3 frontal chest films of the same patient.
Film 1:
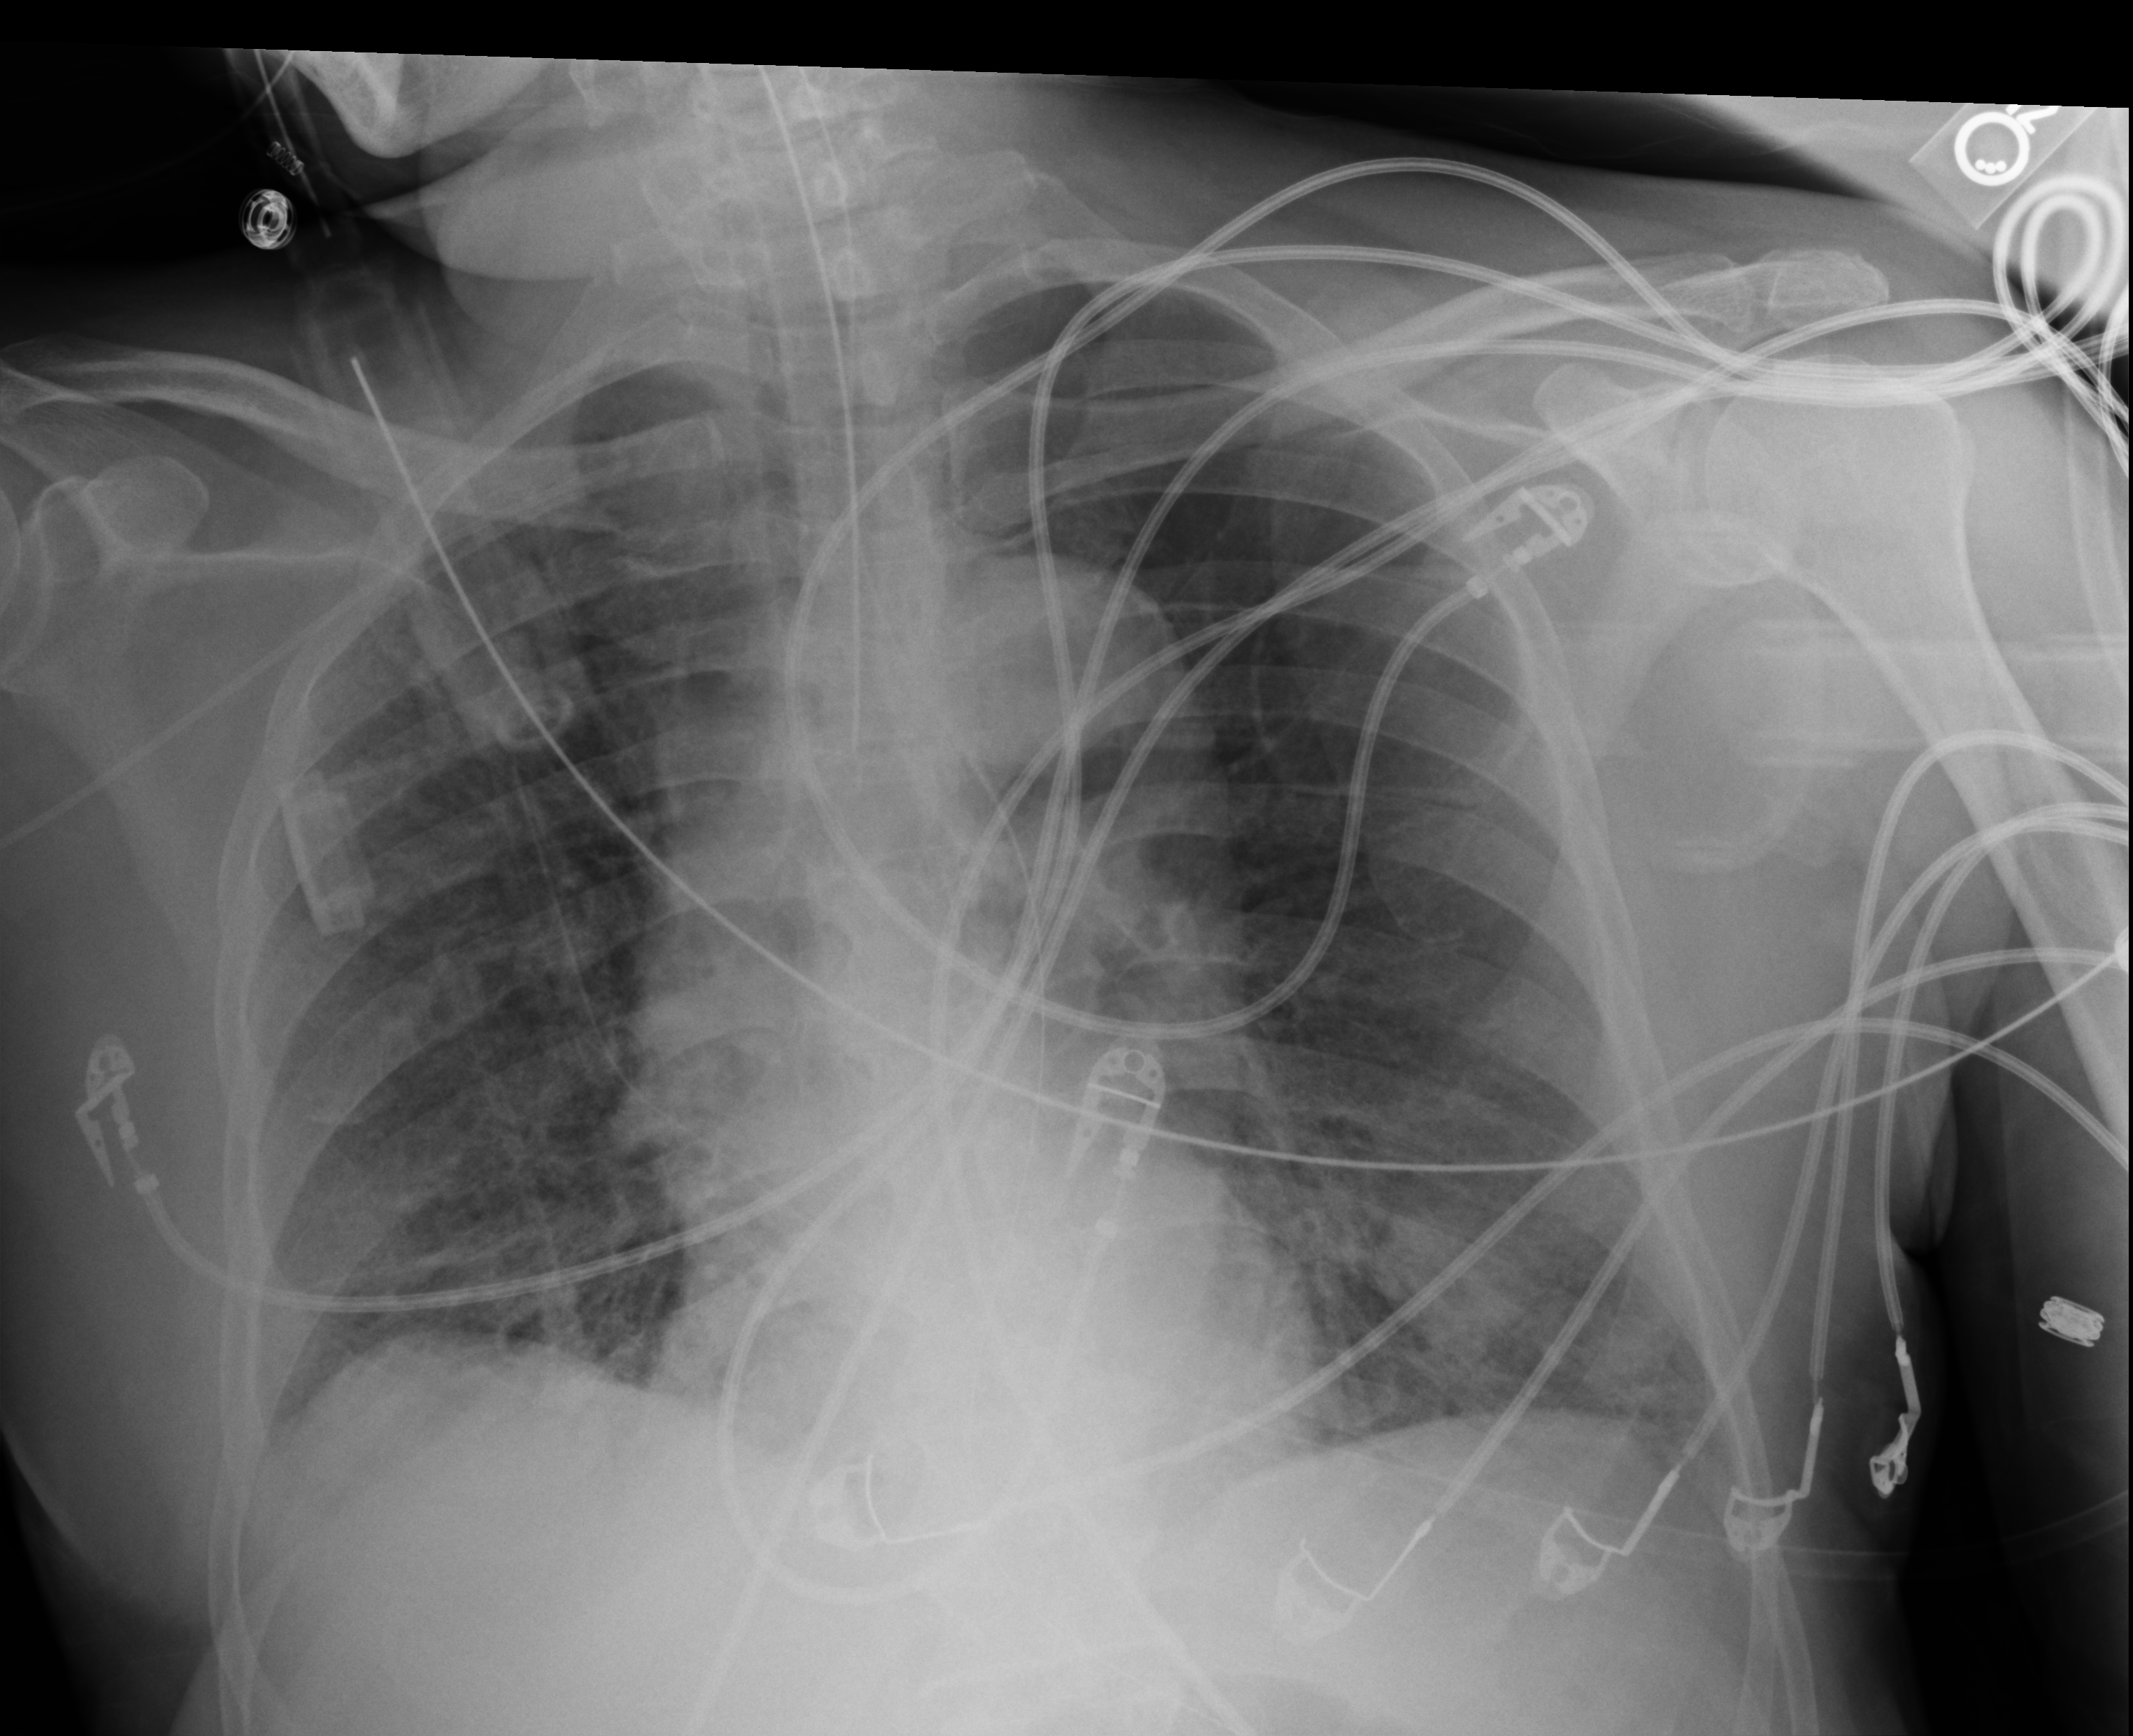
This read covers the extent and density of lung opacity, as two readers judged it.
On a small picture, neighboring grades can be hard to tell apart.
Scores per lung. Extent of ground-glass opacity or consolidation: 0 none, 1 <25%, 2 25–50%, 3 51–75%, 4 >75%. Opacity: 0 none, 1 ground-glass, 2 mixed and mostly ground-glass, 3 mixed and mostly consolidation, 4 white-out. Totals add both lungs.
{"reads": [{"right_extent": 2, "right_opacity": 1, "left_extent": 1, "left_opacity": 1}, {"right_extent": 2, "right_opacity": 1, "left_extent": 1, "left_opacity": 2}]}
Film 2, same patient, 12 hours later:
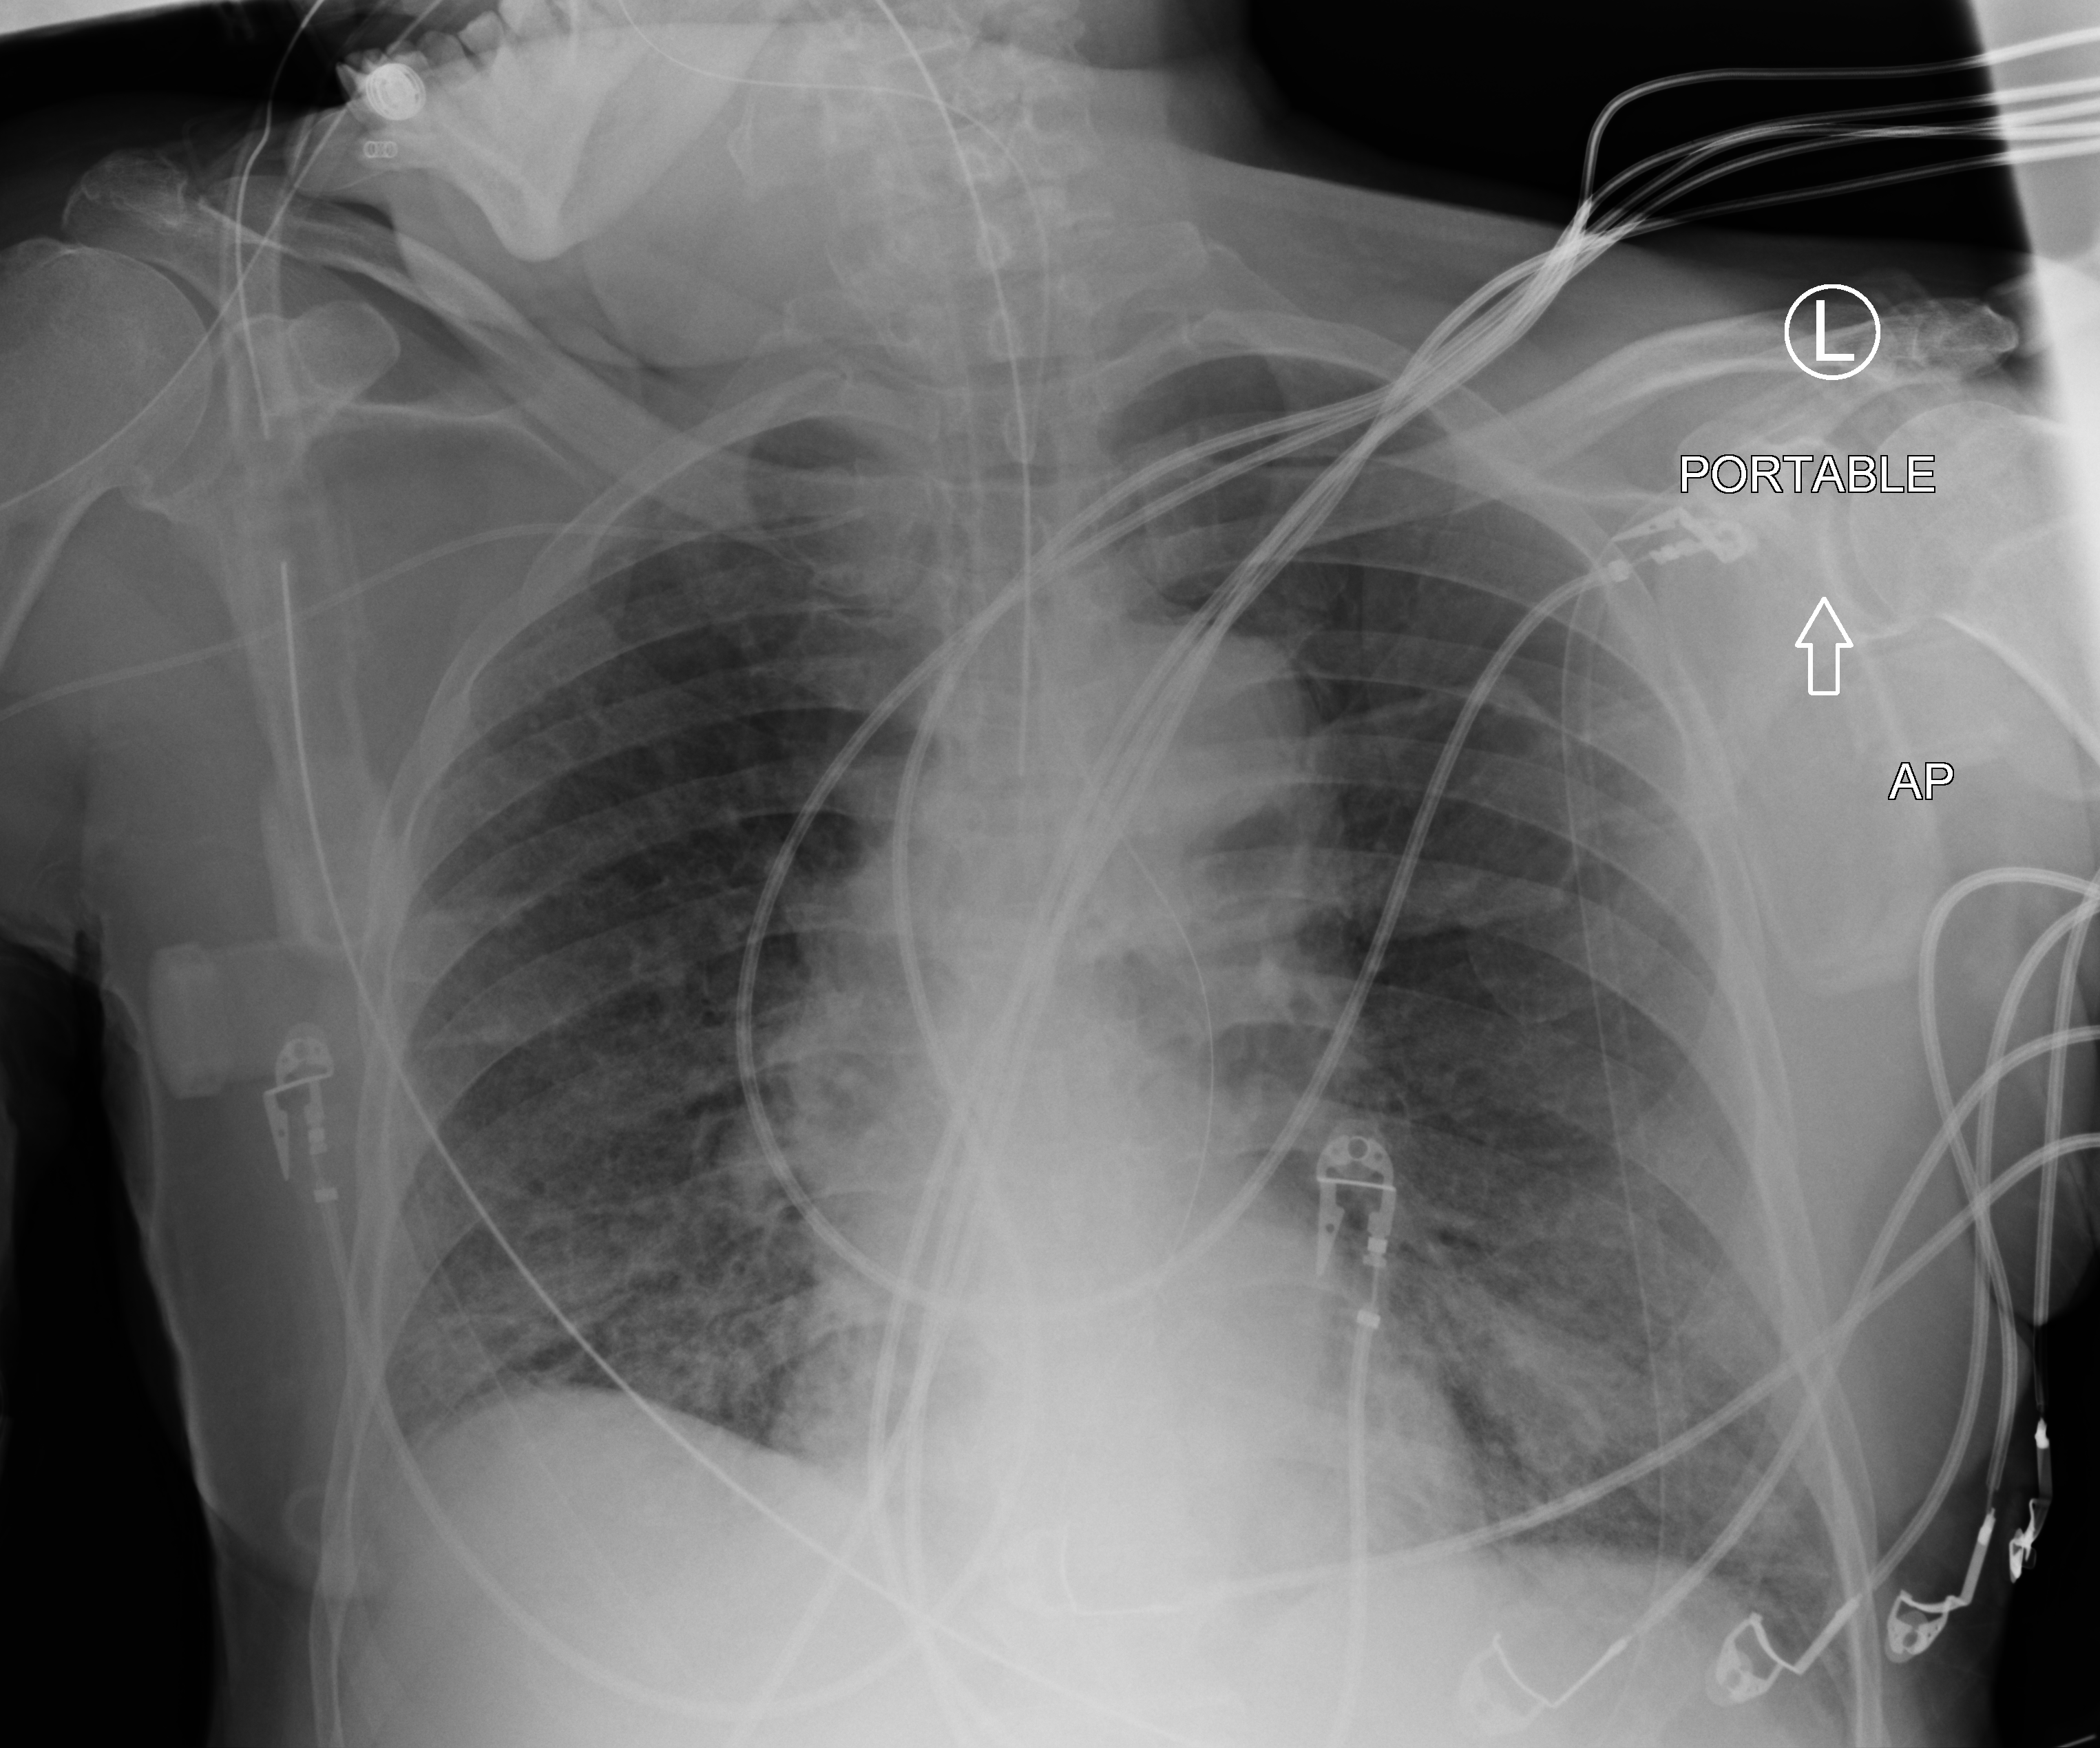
{"reads": [{"right_extent": 1, "right_opacity": 1, "left_extent": 1, "left_opacity": 1}, {"right_extent": 2, "right_opacity": 1, "left_extent": 1, "left_opacity": 2}]}
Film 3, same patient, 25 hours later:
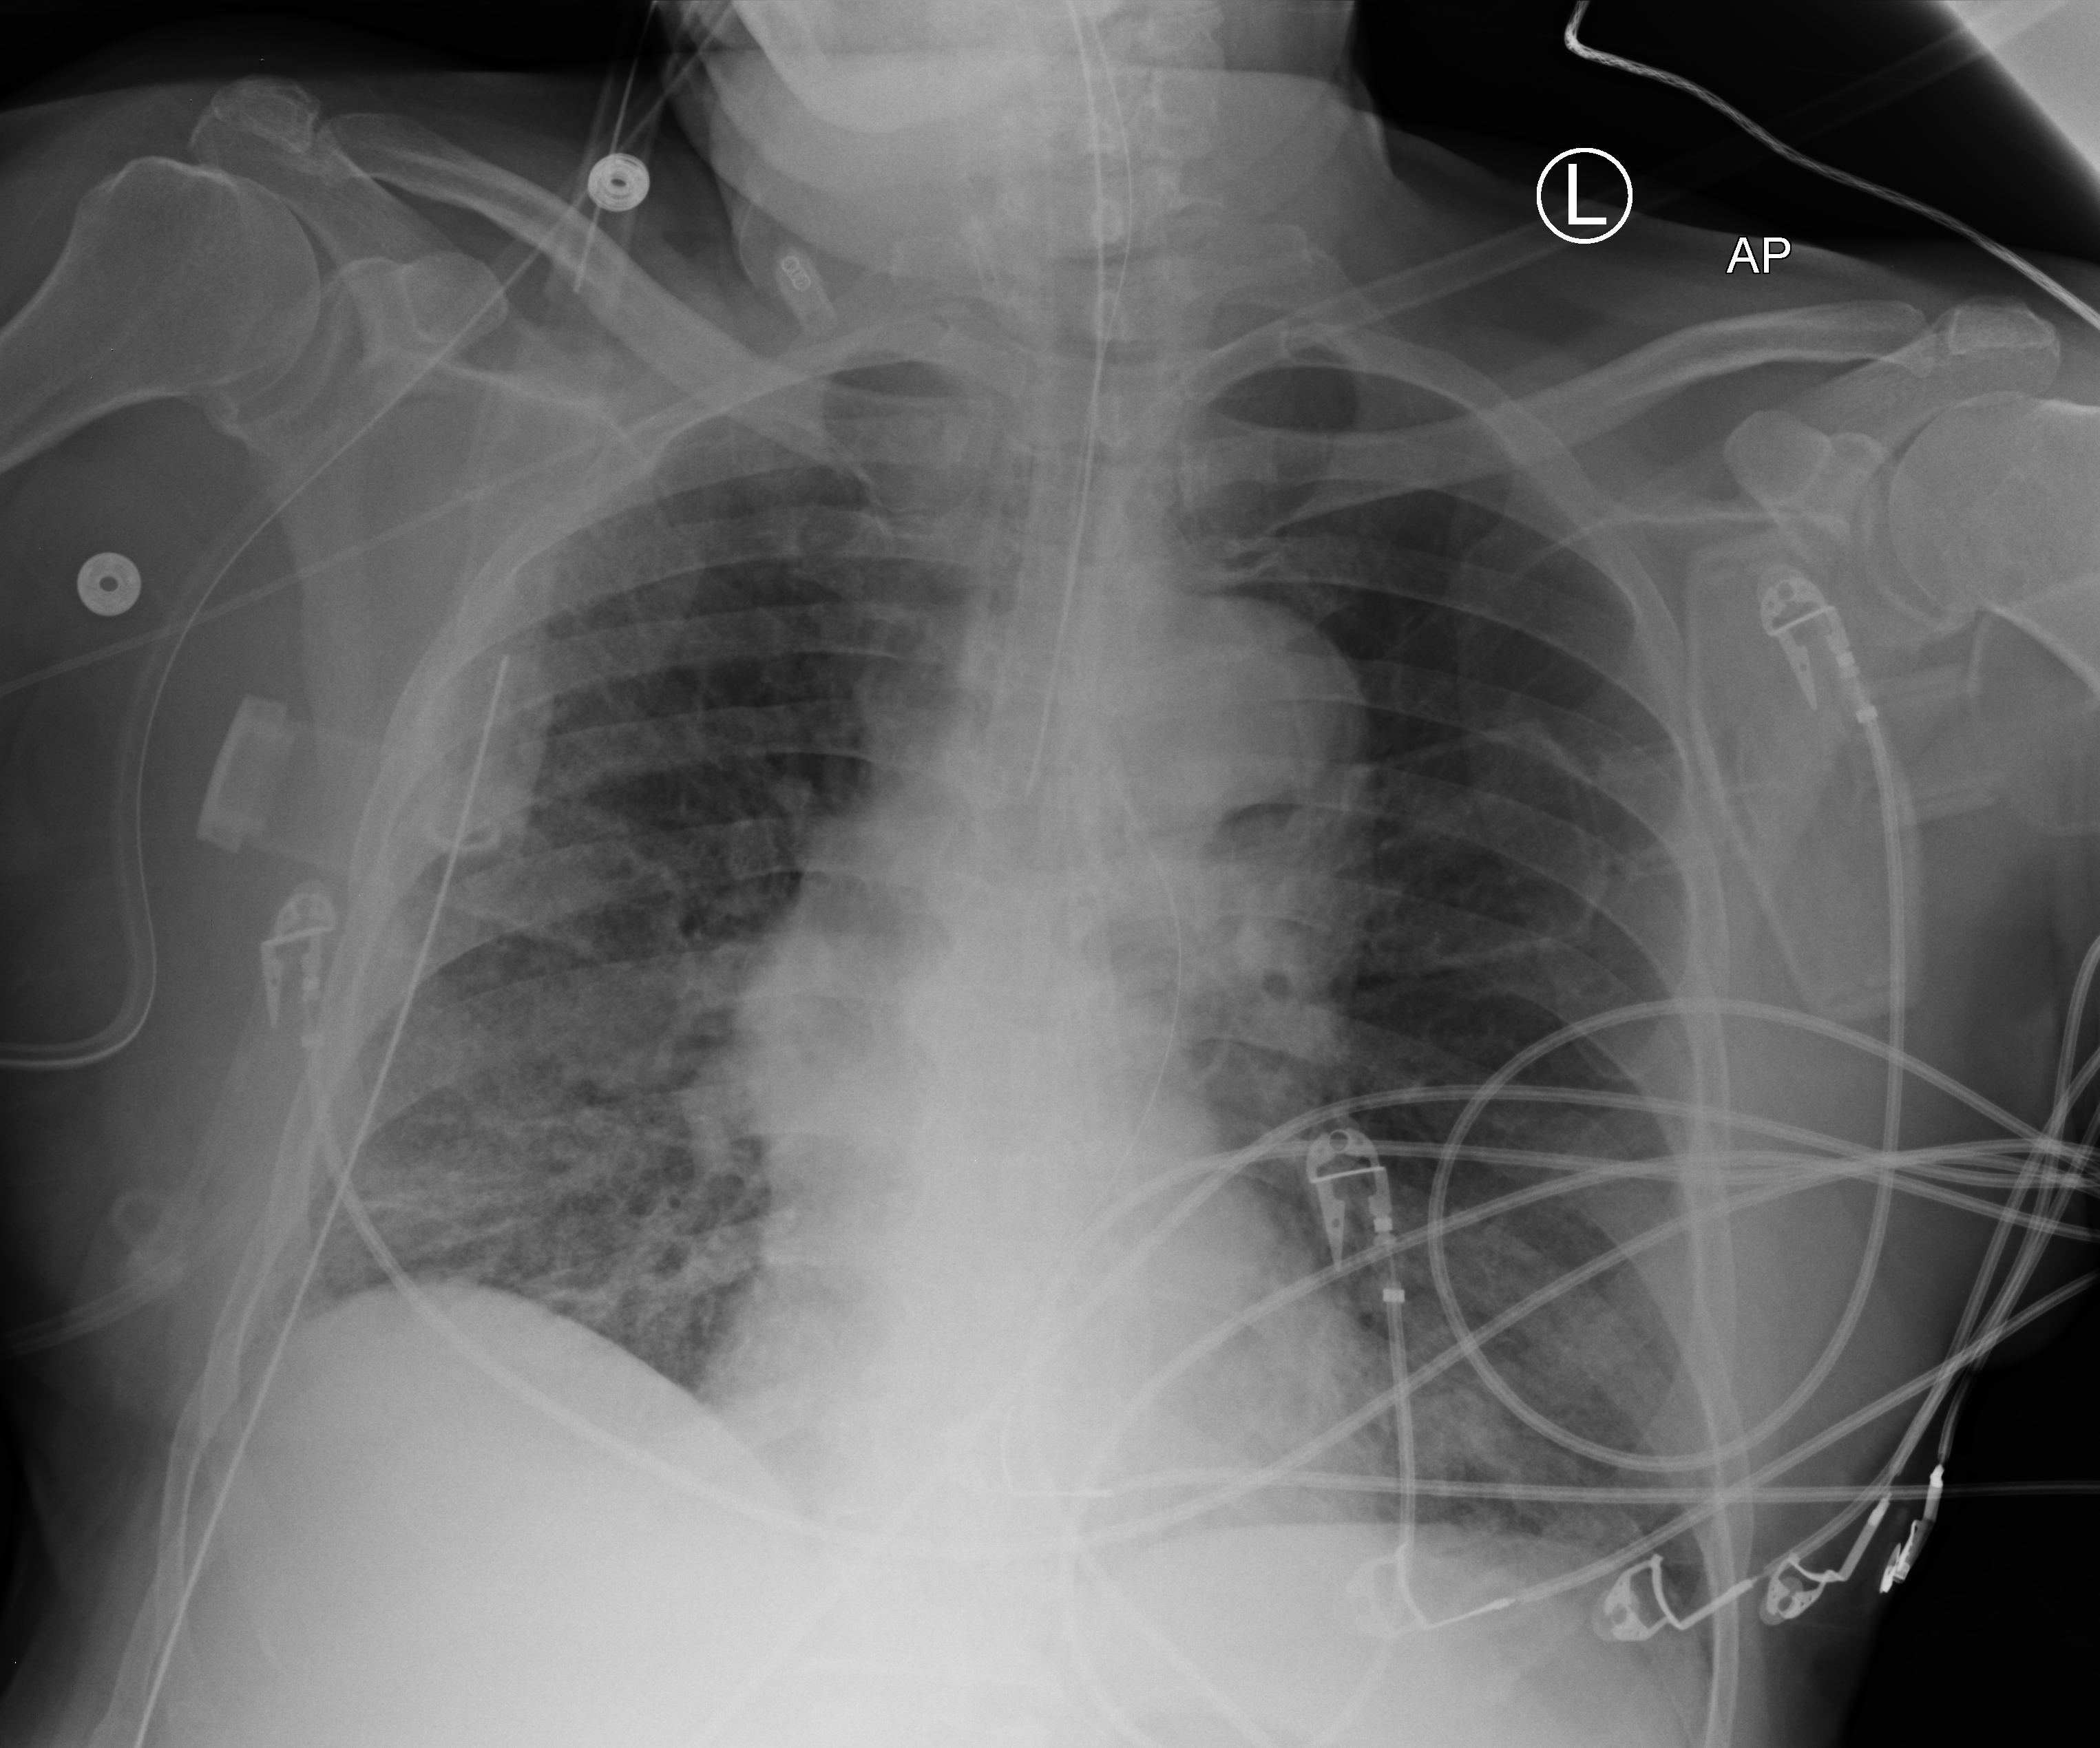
{"reads": [{"right_extent": 2, "right_opacity": 1, "left_extent": 2, "left_opacity": 1}, {"right_extent": 2, "right_opacity": 2, "left_extent": 1, "left_opacity": 2}]}
Mean total extent rose from 3 of 8 on the first film to 3.5 on the last.